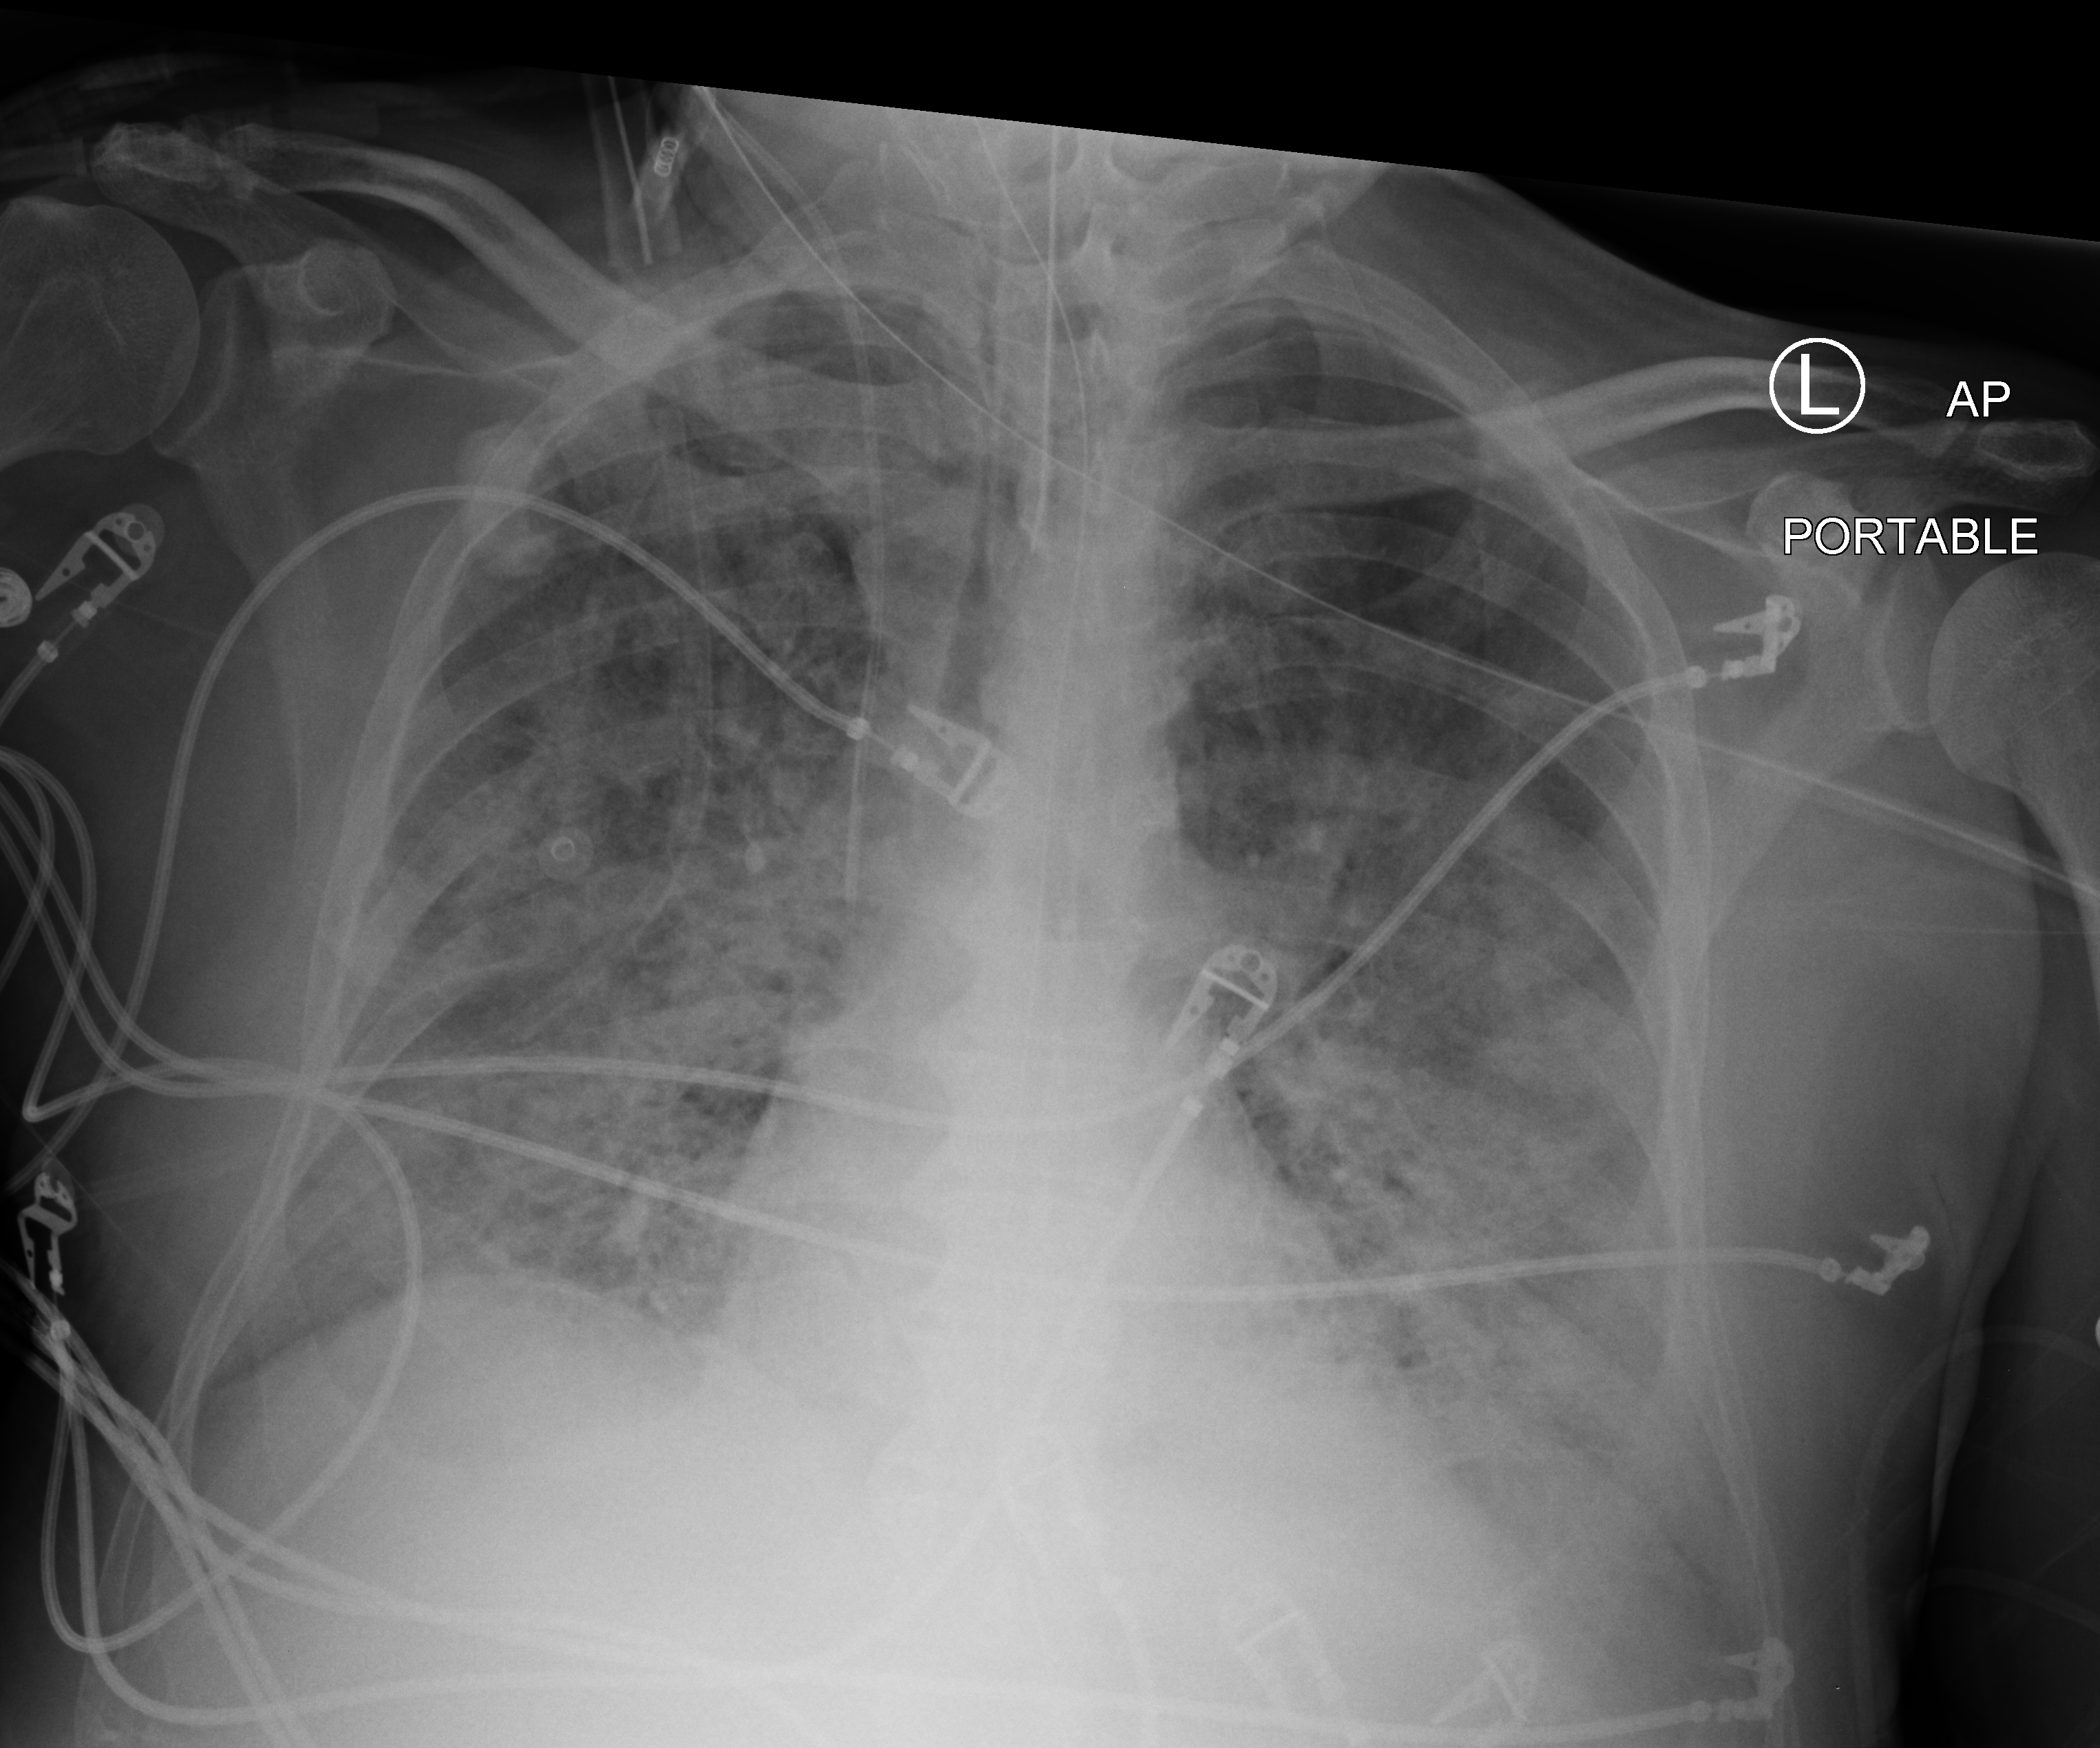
Chest X-ray, frontal view.
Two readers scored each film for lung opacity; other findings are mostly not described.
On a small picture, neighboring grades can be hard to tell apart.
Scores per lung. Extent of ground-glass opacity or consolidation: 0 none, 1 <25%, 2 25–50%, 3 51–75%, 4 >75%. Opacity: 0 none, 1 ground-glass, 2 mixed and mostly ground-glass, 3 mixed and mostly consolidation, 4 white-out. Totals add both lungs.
{"reads": [{"right_extent": 4, "right_opacity": 3, "left_extent": 4, "left_opacity": 3}, {"right_extent": 4, "right_opacity": 3, "left_extent": 4, "left_opacity": 3}]}